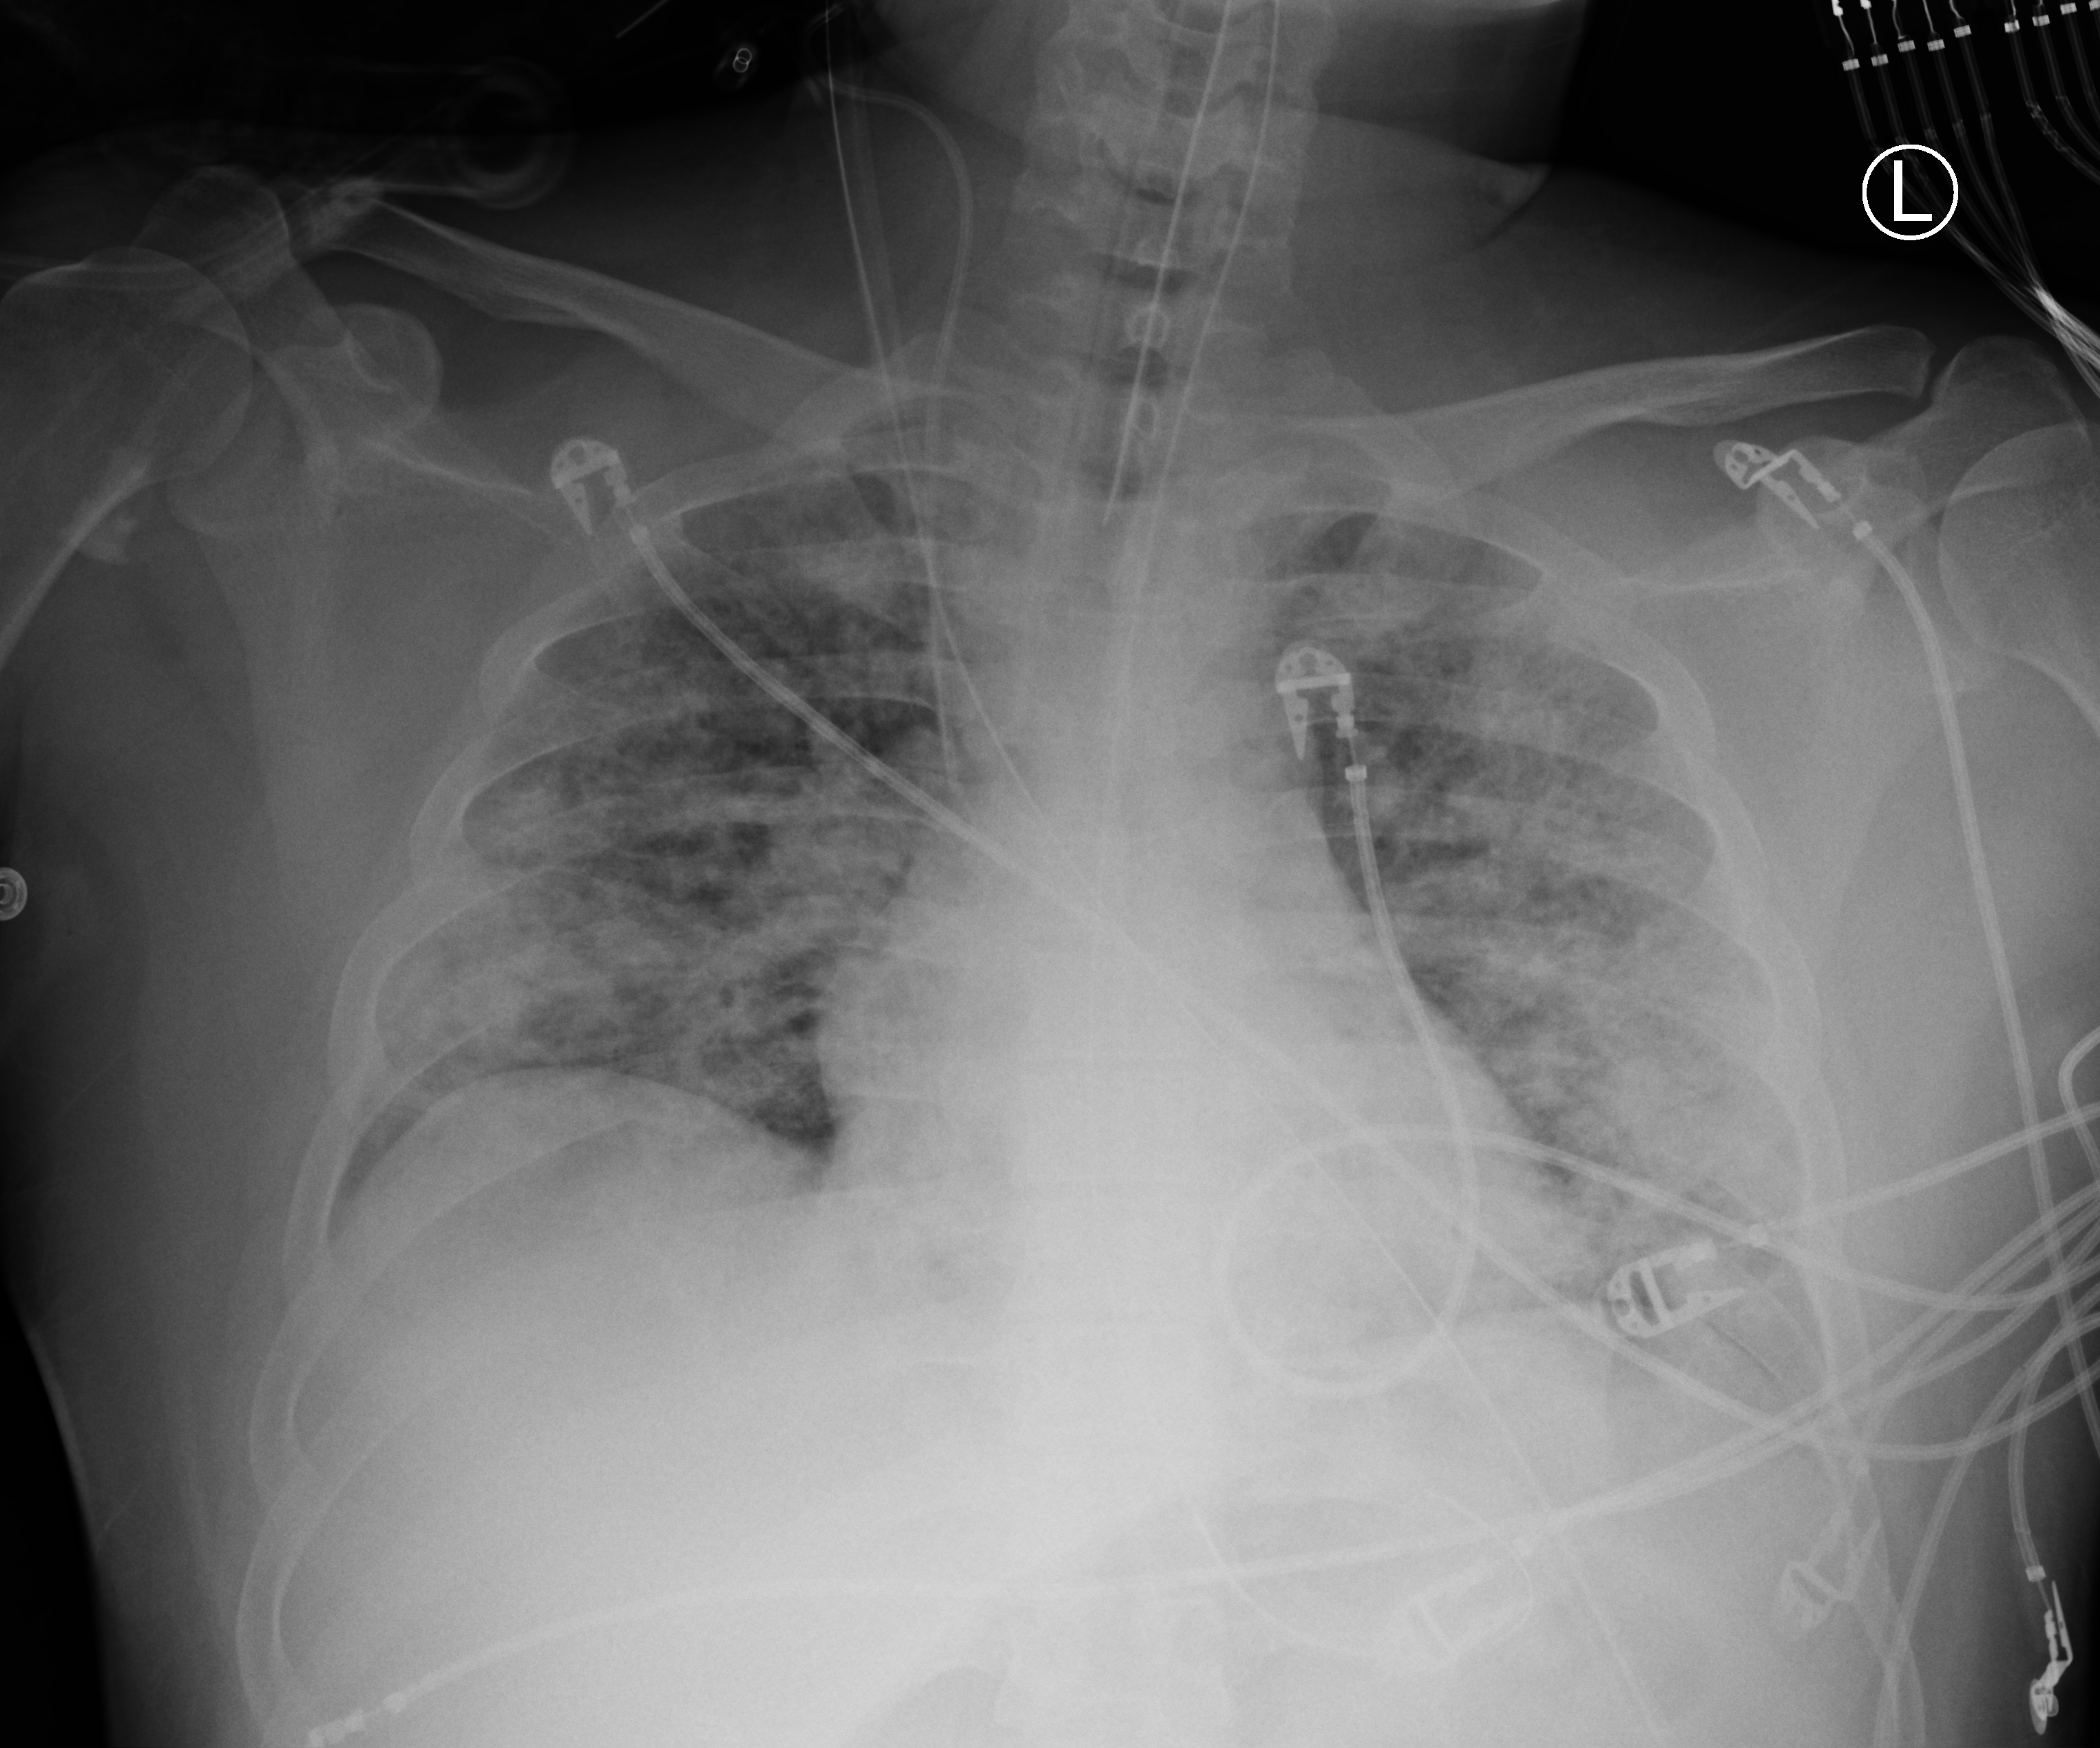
Frontal chest film.
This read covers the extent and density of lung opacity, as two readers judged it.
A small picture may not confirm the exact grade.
Right lung: mixed opacity, mostly consolidation, involving over 75%. Left lung: one reader saw the densest grade of opacity (grade 4, white-out), involving over 75%; the other saw mixed opacity, mostly consolidation, involving over 75%.